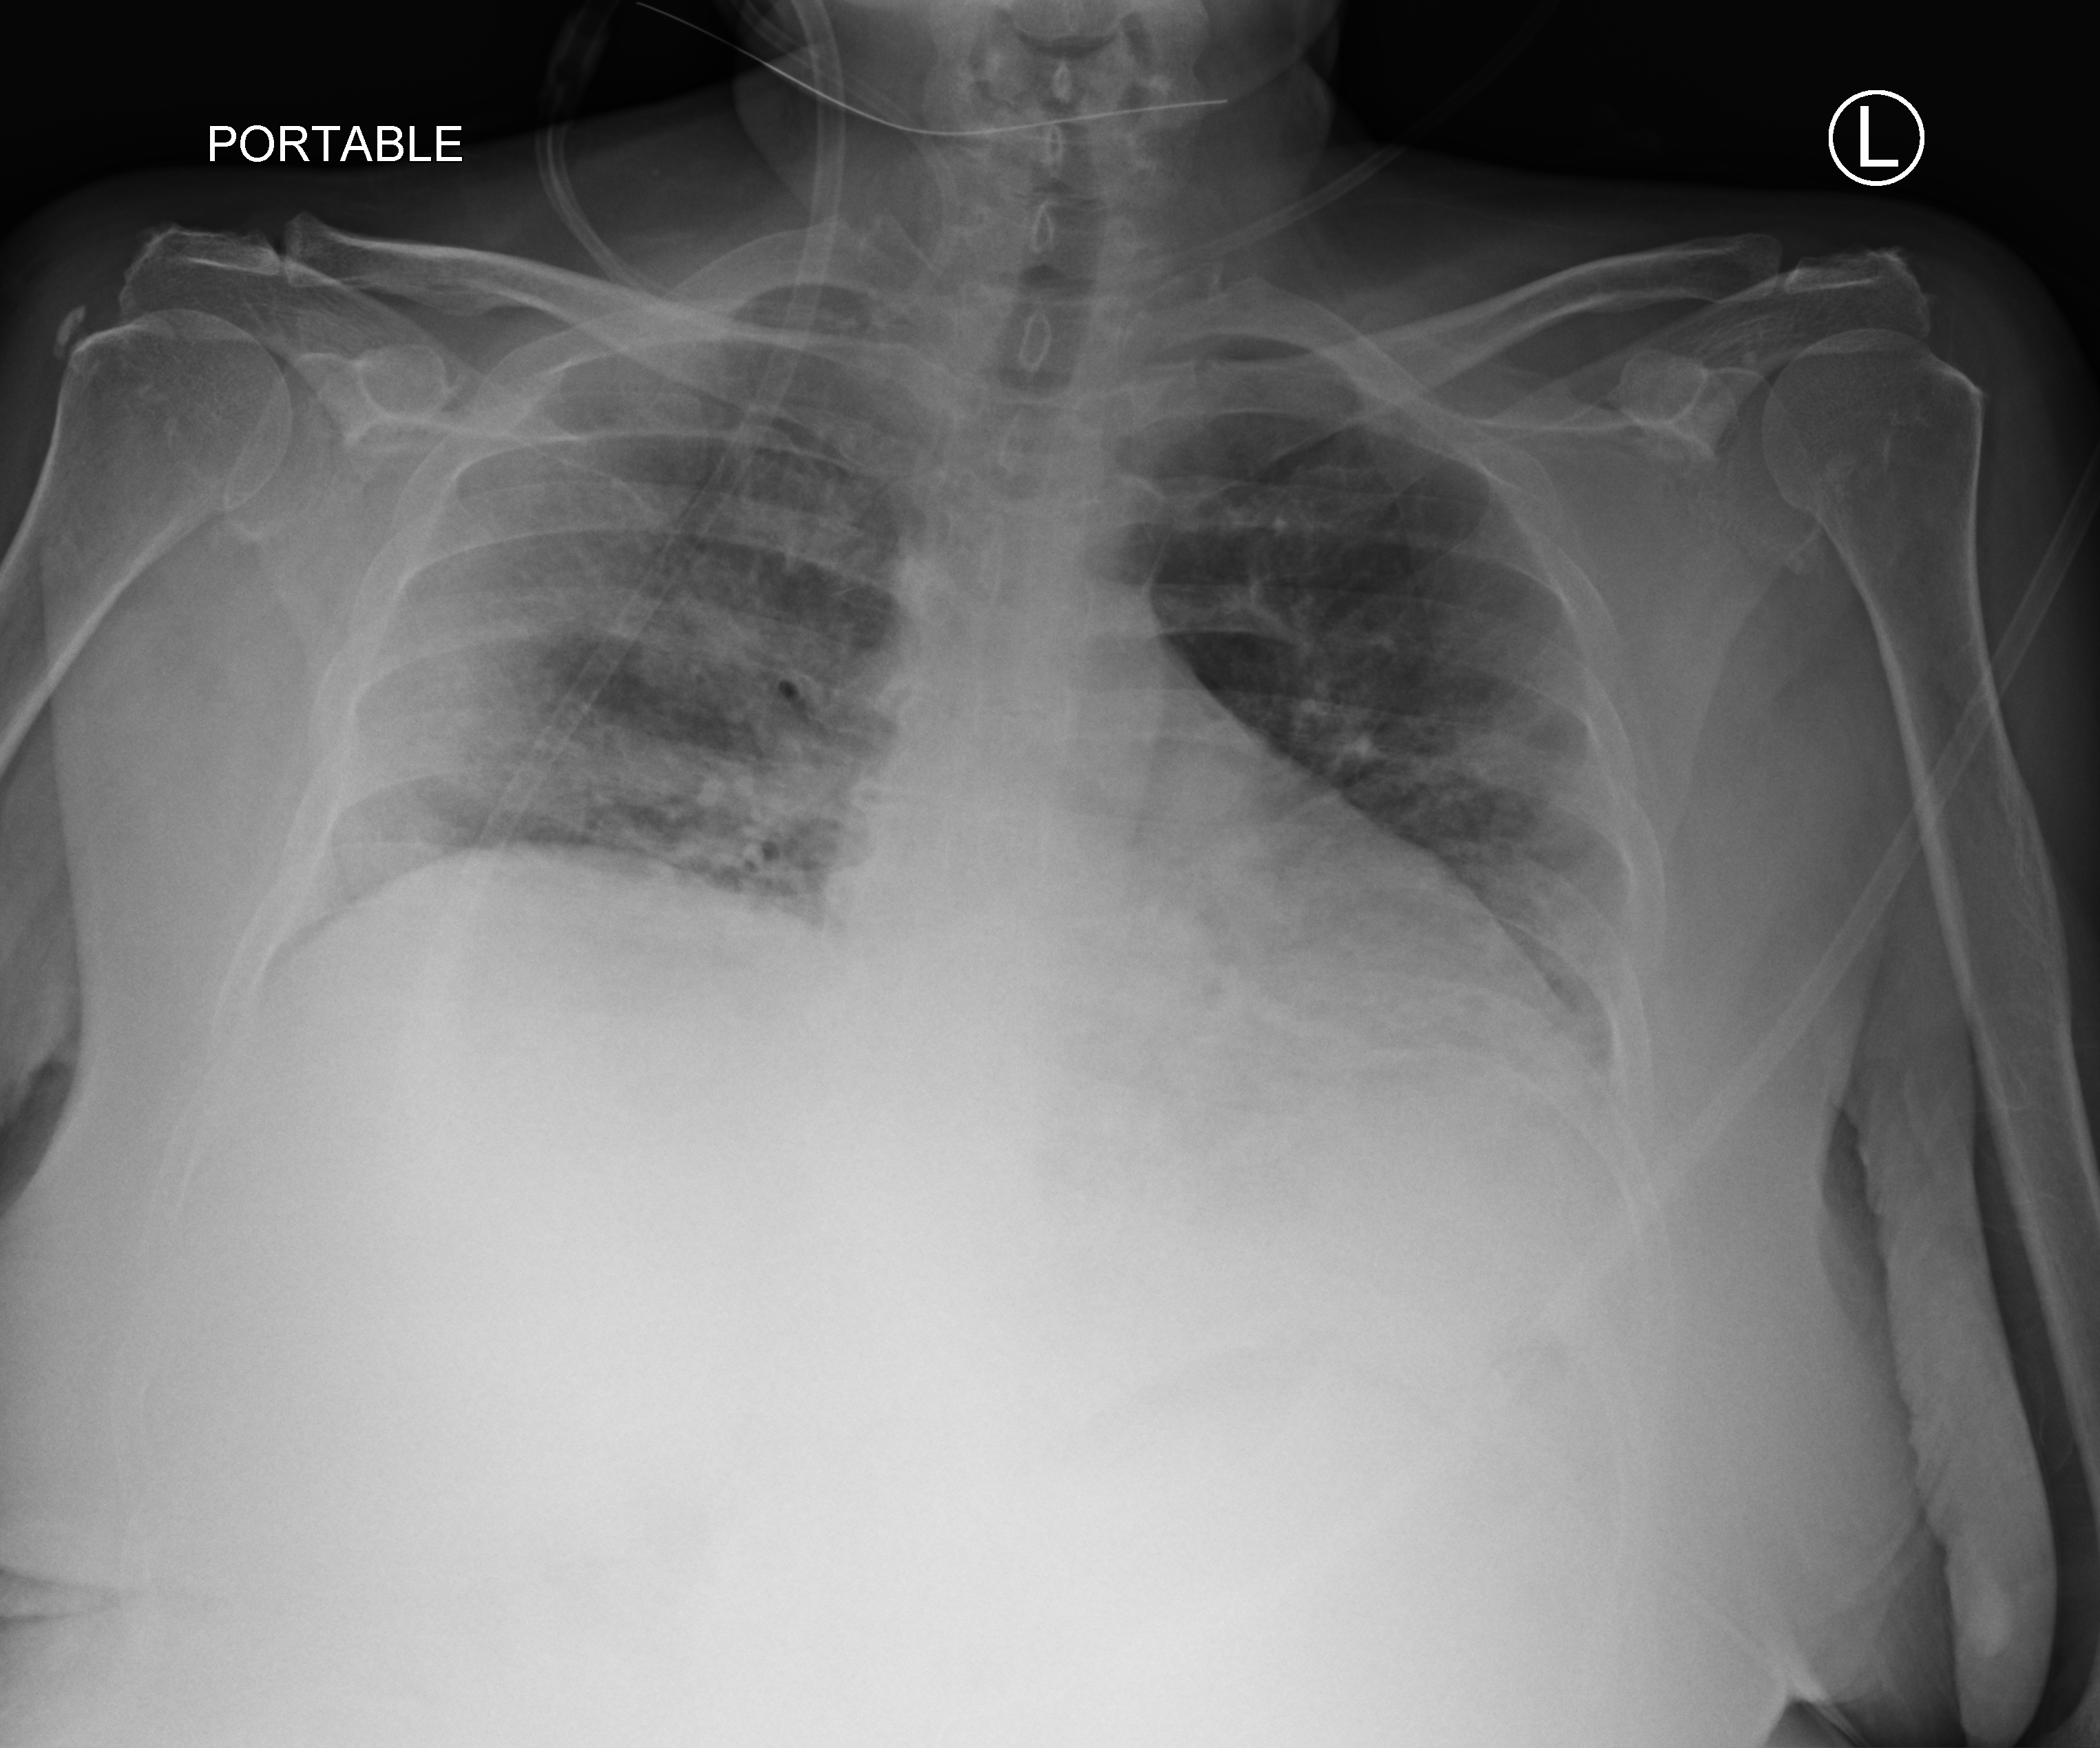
Chest X-ray, frontal view.
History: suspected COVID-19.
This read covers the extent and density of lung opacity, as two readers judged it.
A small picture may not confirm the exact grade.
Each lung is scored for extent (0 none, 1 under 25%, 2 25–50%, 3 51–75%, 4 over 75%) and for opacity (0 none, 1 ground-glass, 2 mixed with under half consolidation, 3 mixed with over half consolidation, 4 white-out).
Reader 1: extent right 3, left 2 (total 5); opacity right 3, left 2 (total 5).
Reader 2: extent right 3, left 2 (total 5); opacity right 2, left 2 (total 4).